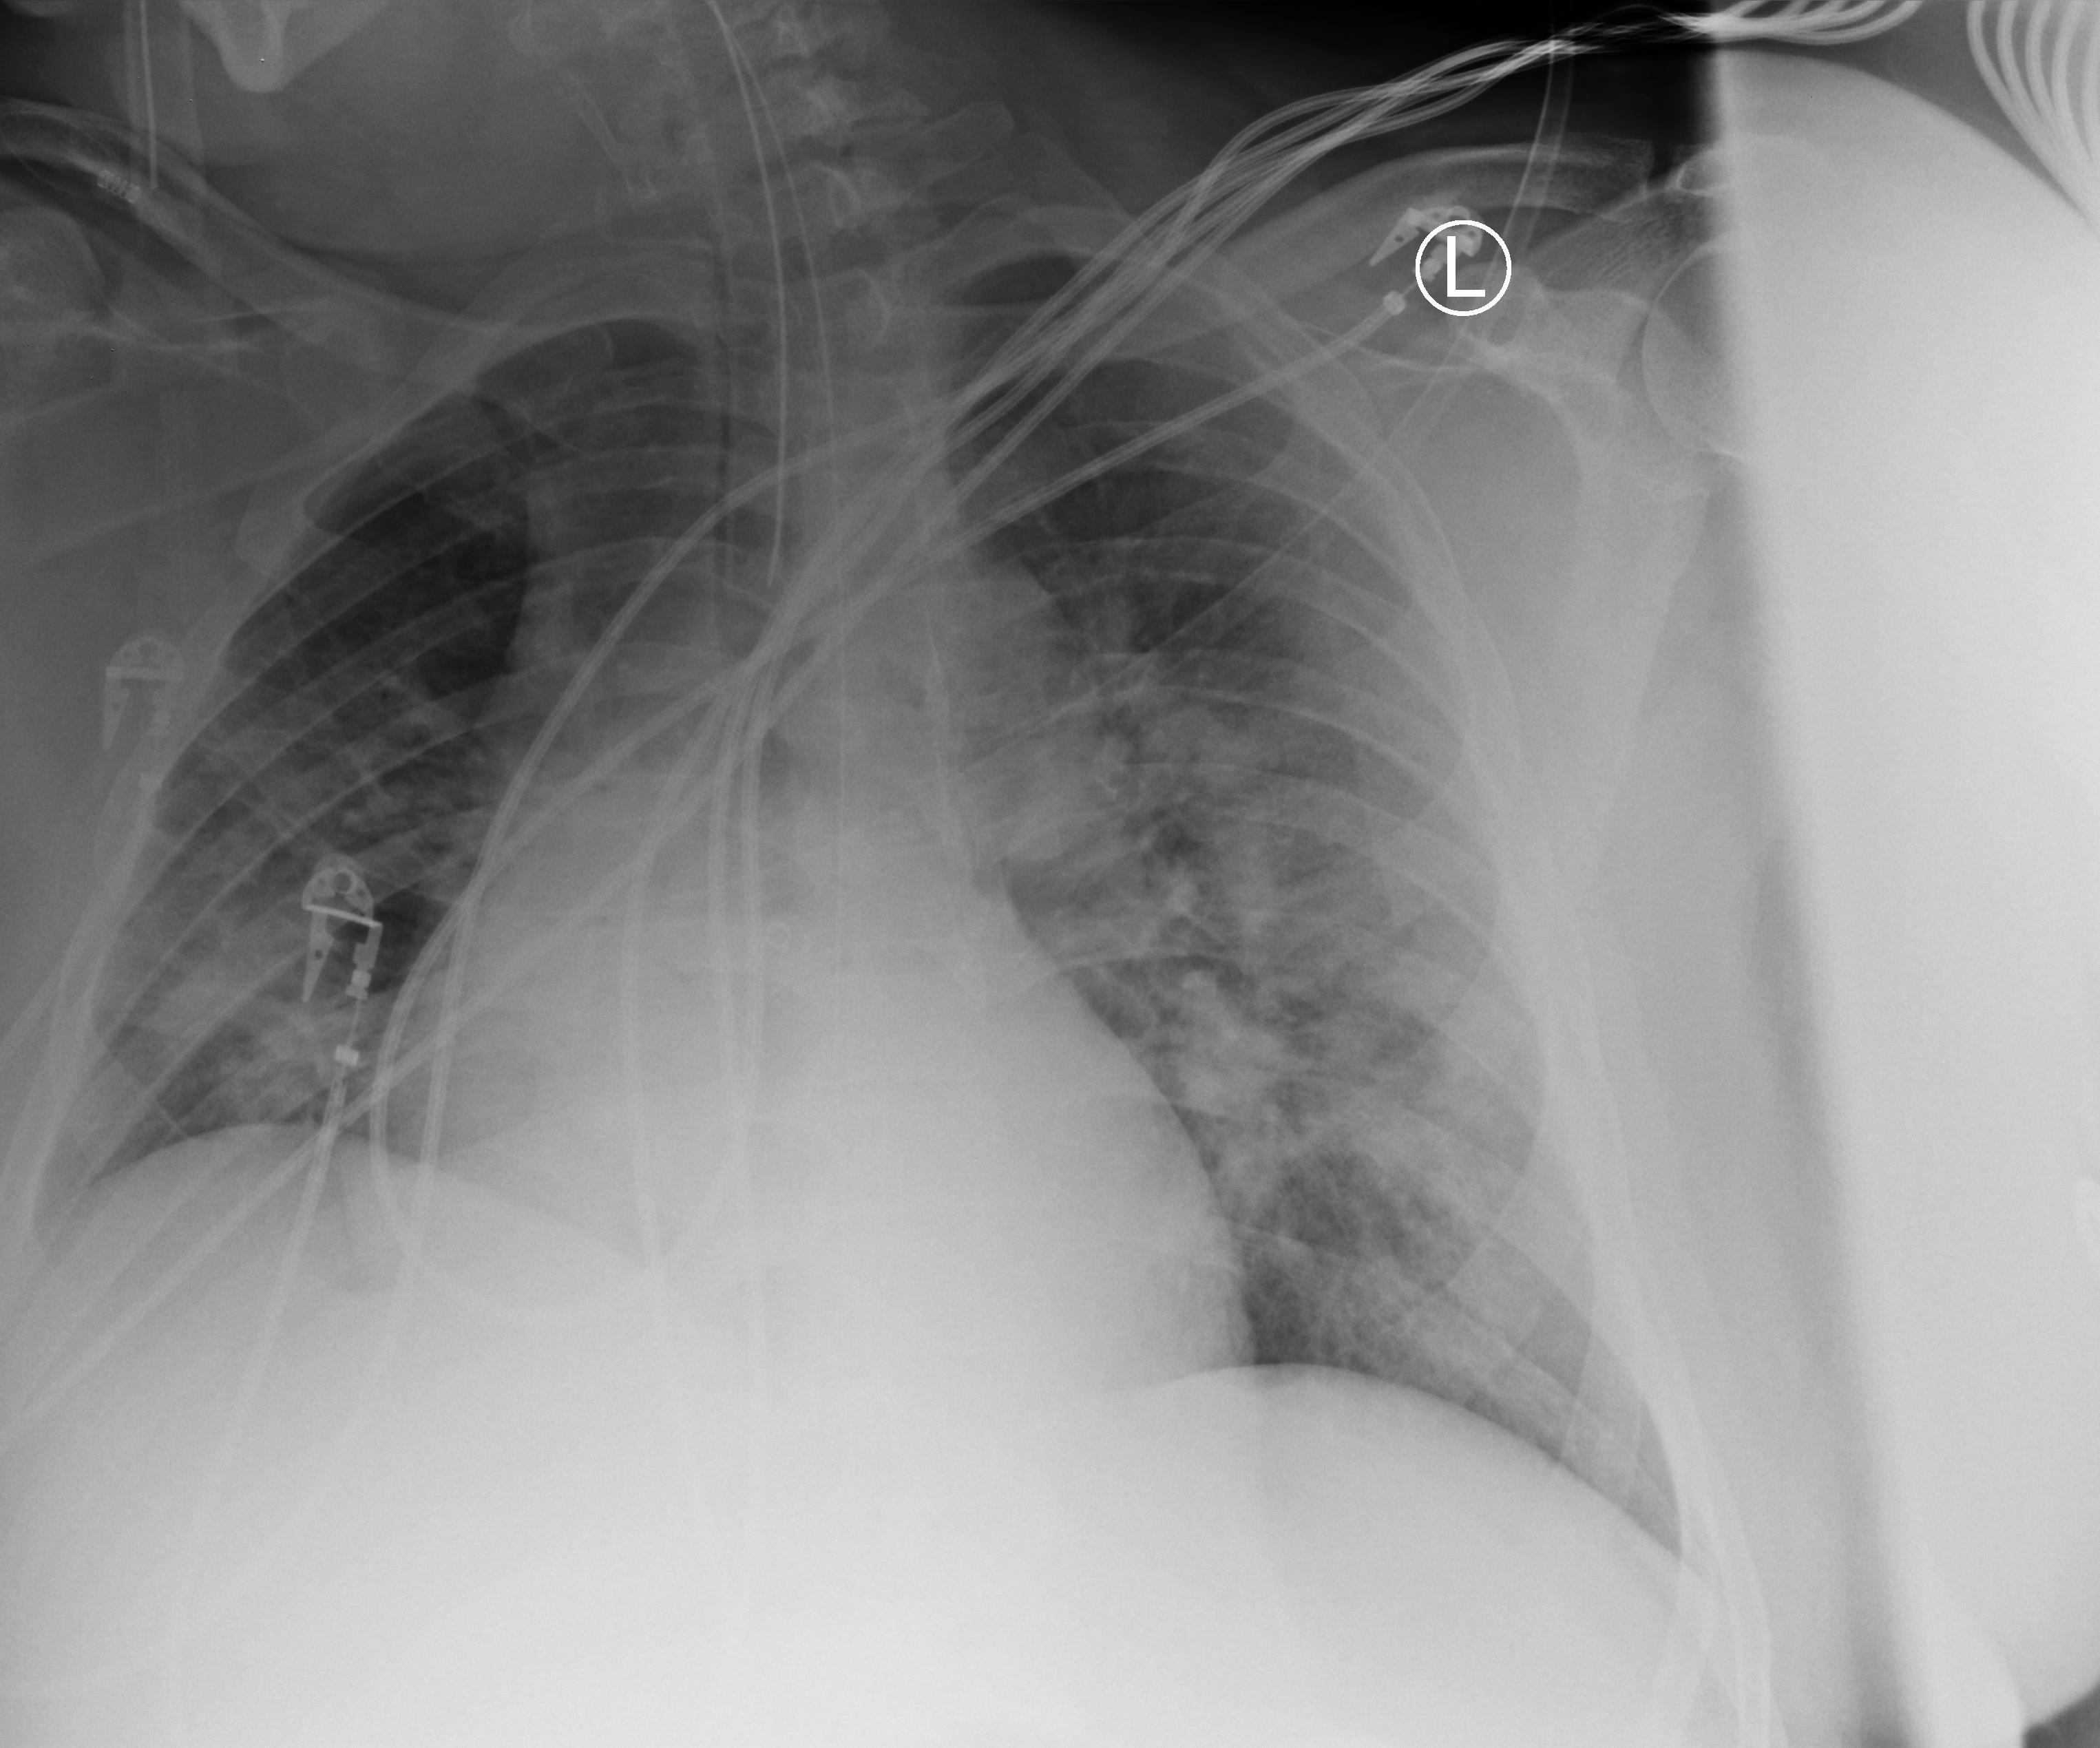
Frontal chest film.
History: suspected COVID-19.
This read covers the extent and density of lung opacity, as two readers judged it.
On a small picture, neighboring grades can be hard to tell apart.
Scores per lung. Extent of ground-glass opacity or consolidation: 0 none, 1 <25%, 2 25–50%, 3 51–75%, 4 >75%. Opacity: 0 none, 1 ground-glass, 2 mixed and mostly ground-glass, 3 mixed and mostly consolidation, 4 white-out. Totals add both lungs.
{"reads": [{"right_extent": 3, "right_opacity": 2, "left_extent": 4, "left_opacity": 2}, {"right_extent": 3, "right_opacity": 2, "left_extent": 3, "left_opacity": 2}]}